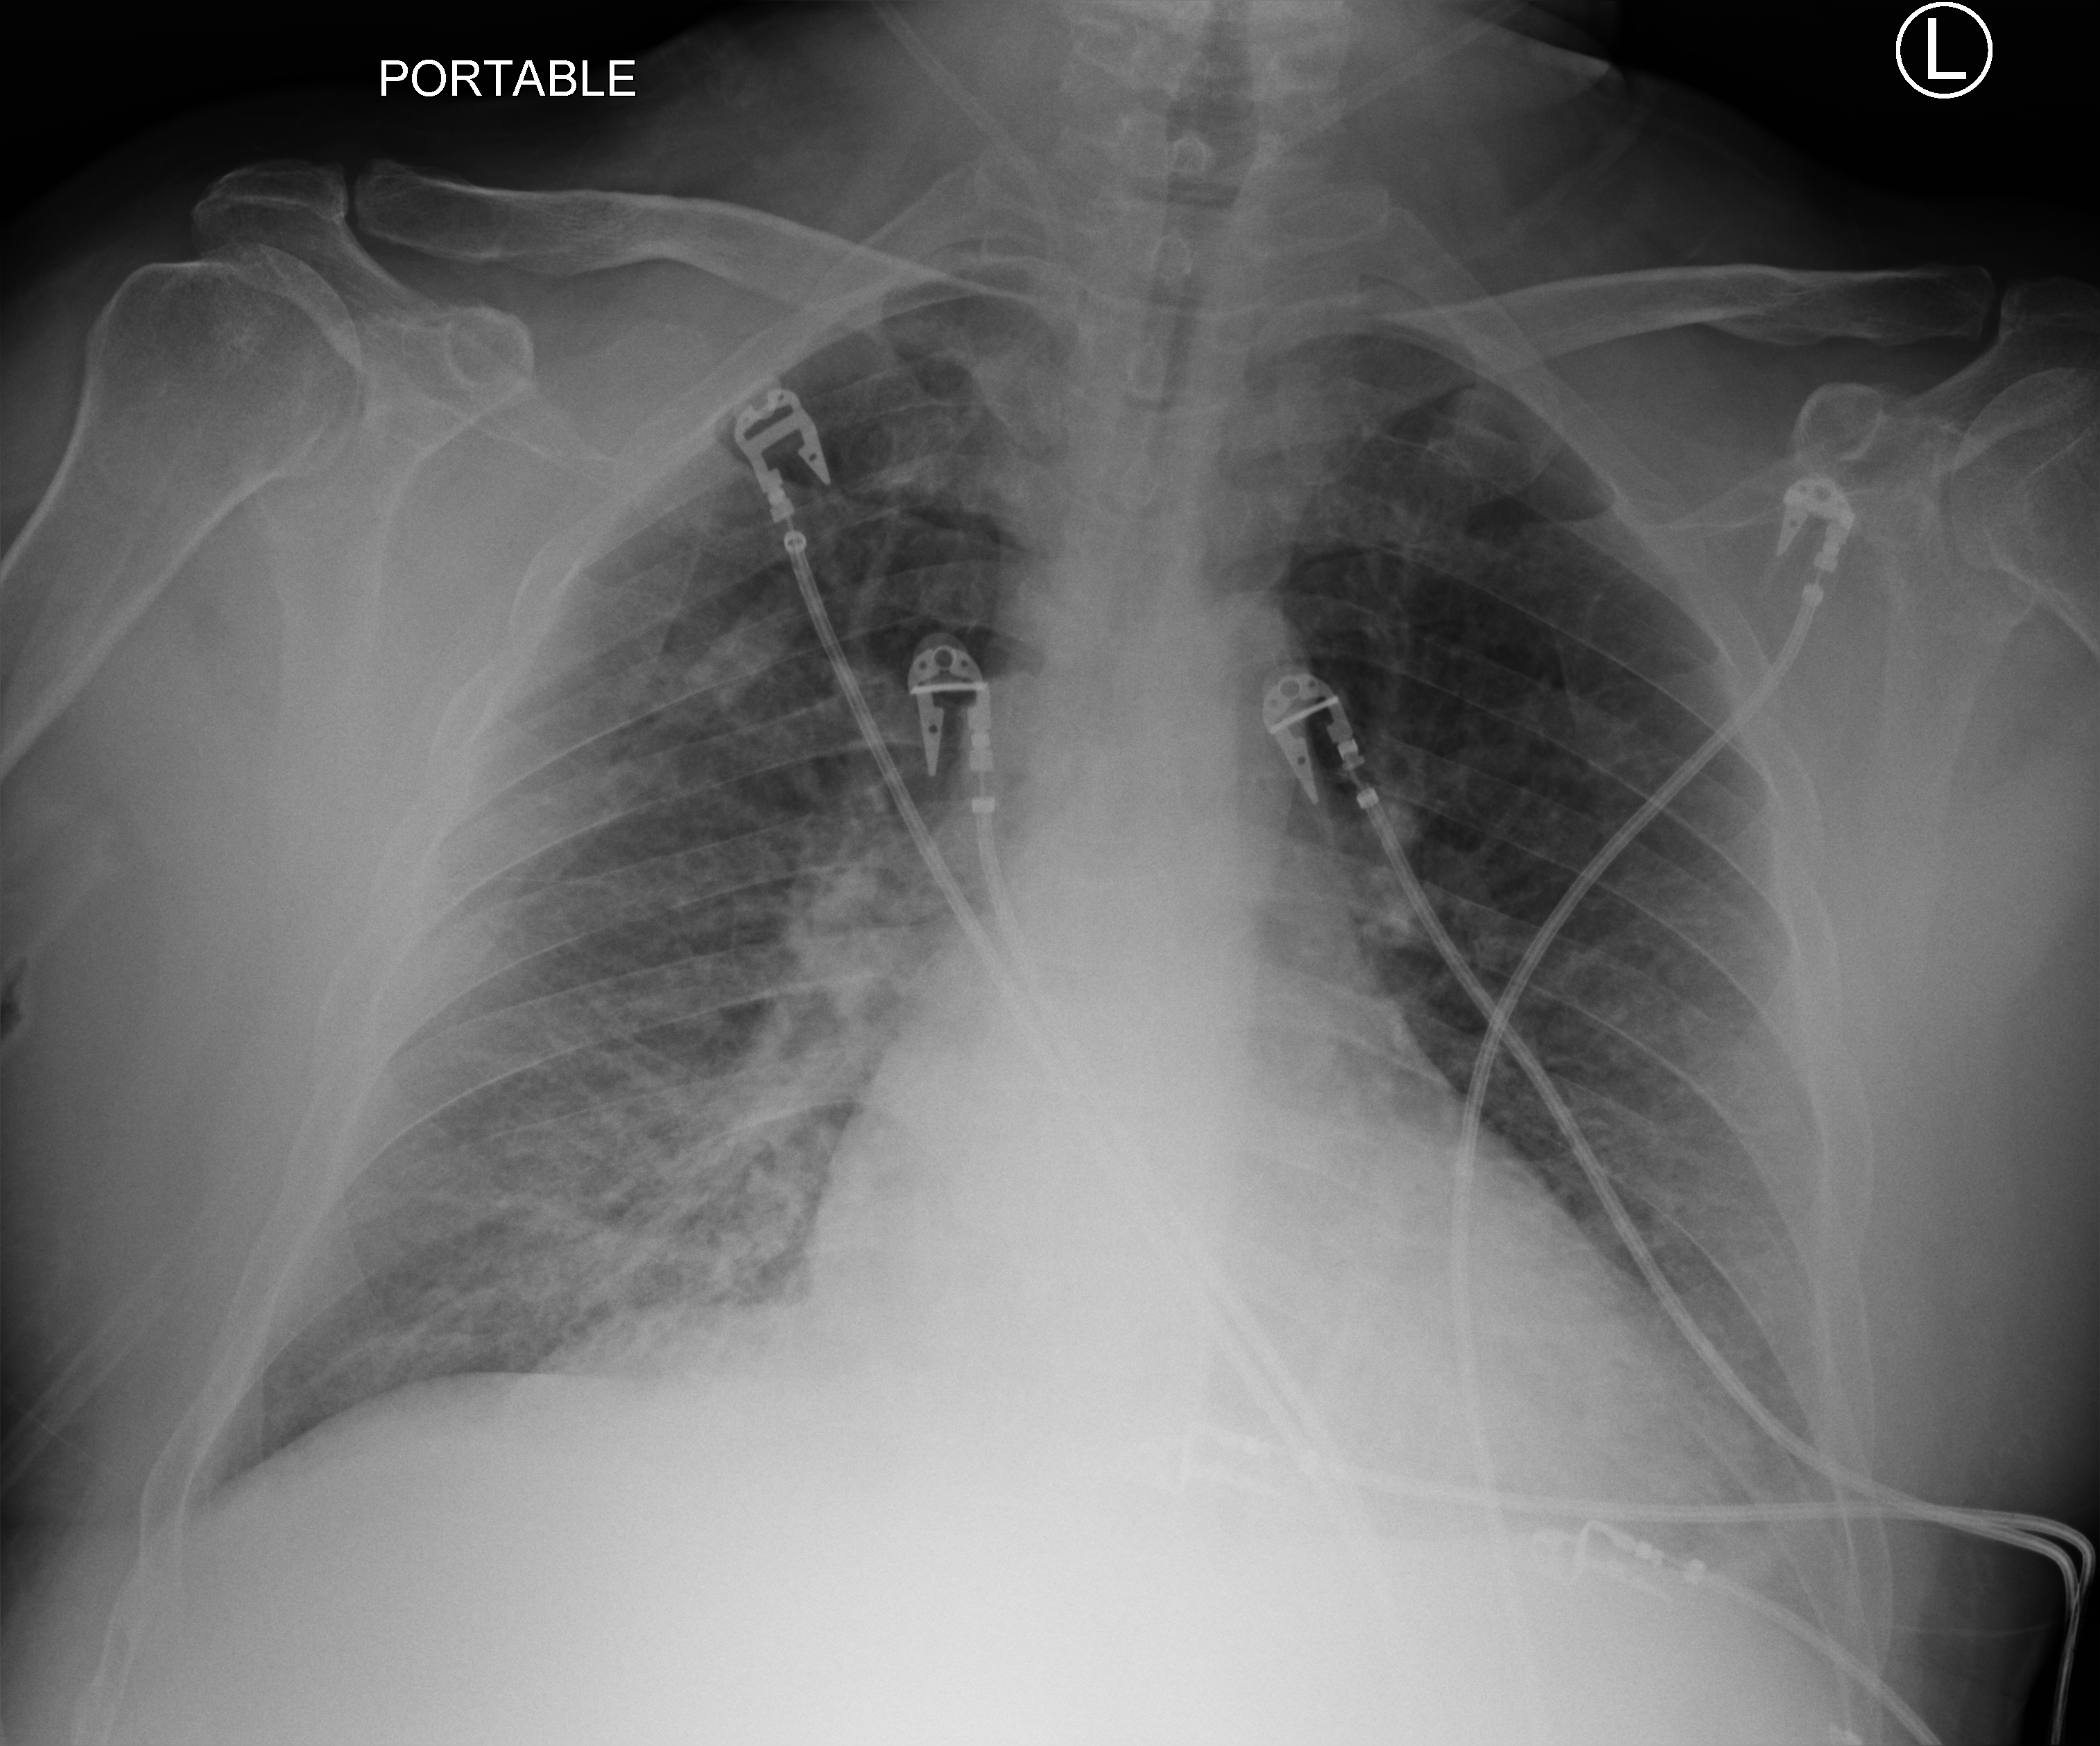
Frontal chest film.
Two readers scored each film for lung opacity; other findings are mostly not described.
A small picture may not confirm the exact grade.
Right lung: mixed opacity, mostly ground-glass, involving up to 50% (readers differ). Left lung: one reader saw ground-glass opacity, involving 25–50%; the other saw mixed opacity, mostly ground-glass, involving under 25%.